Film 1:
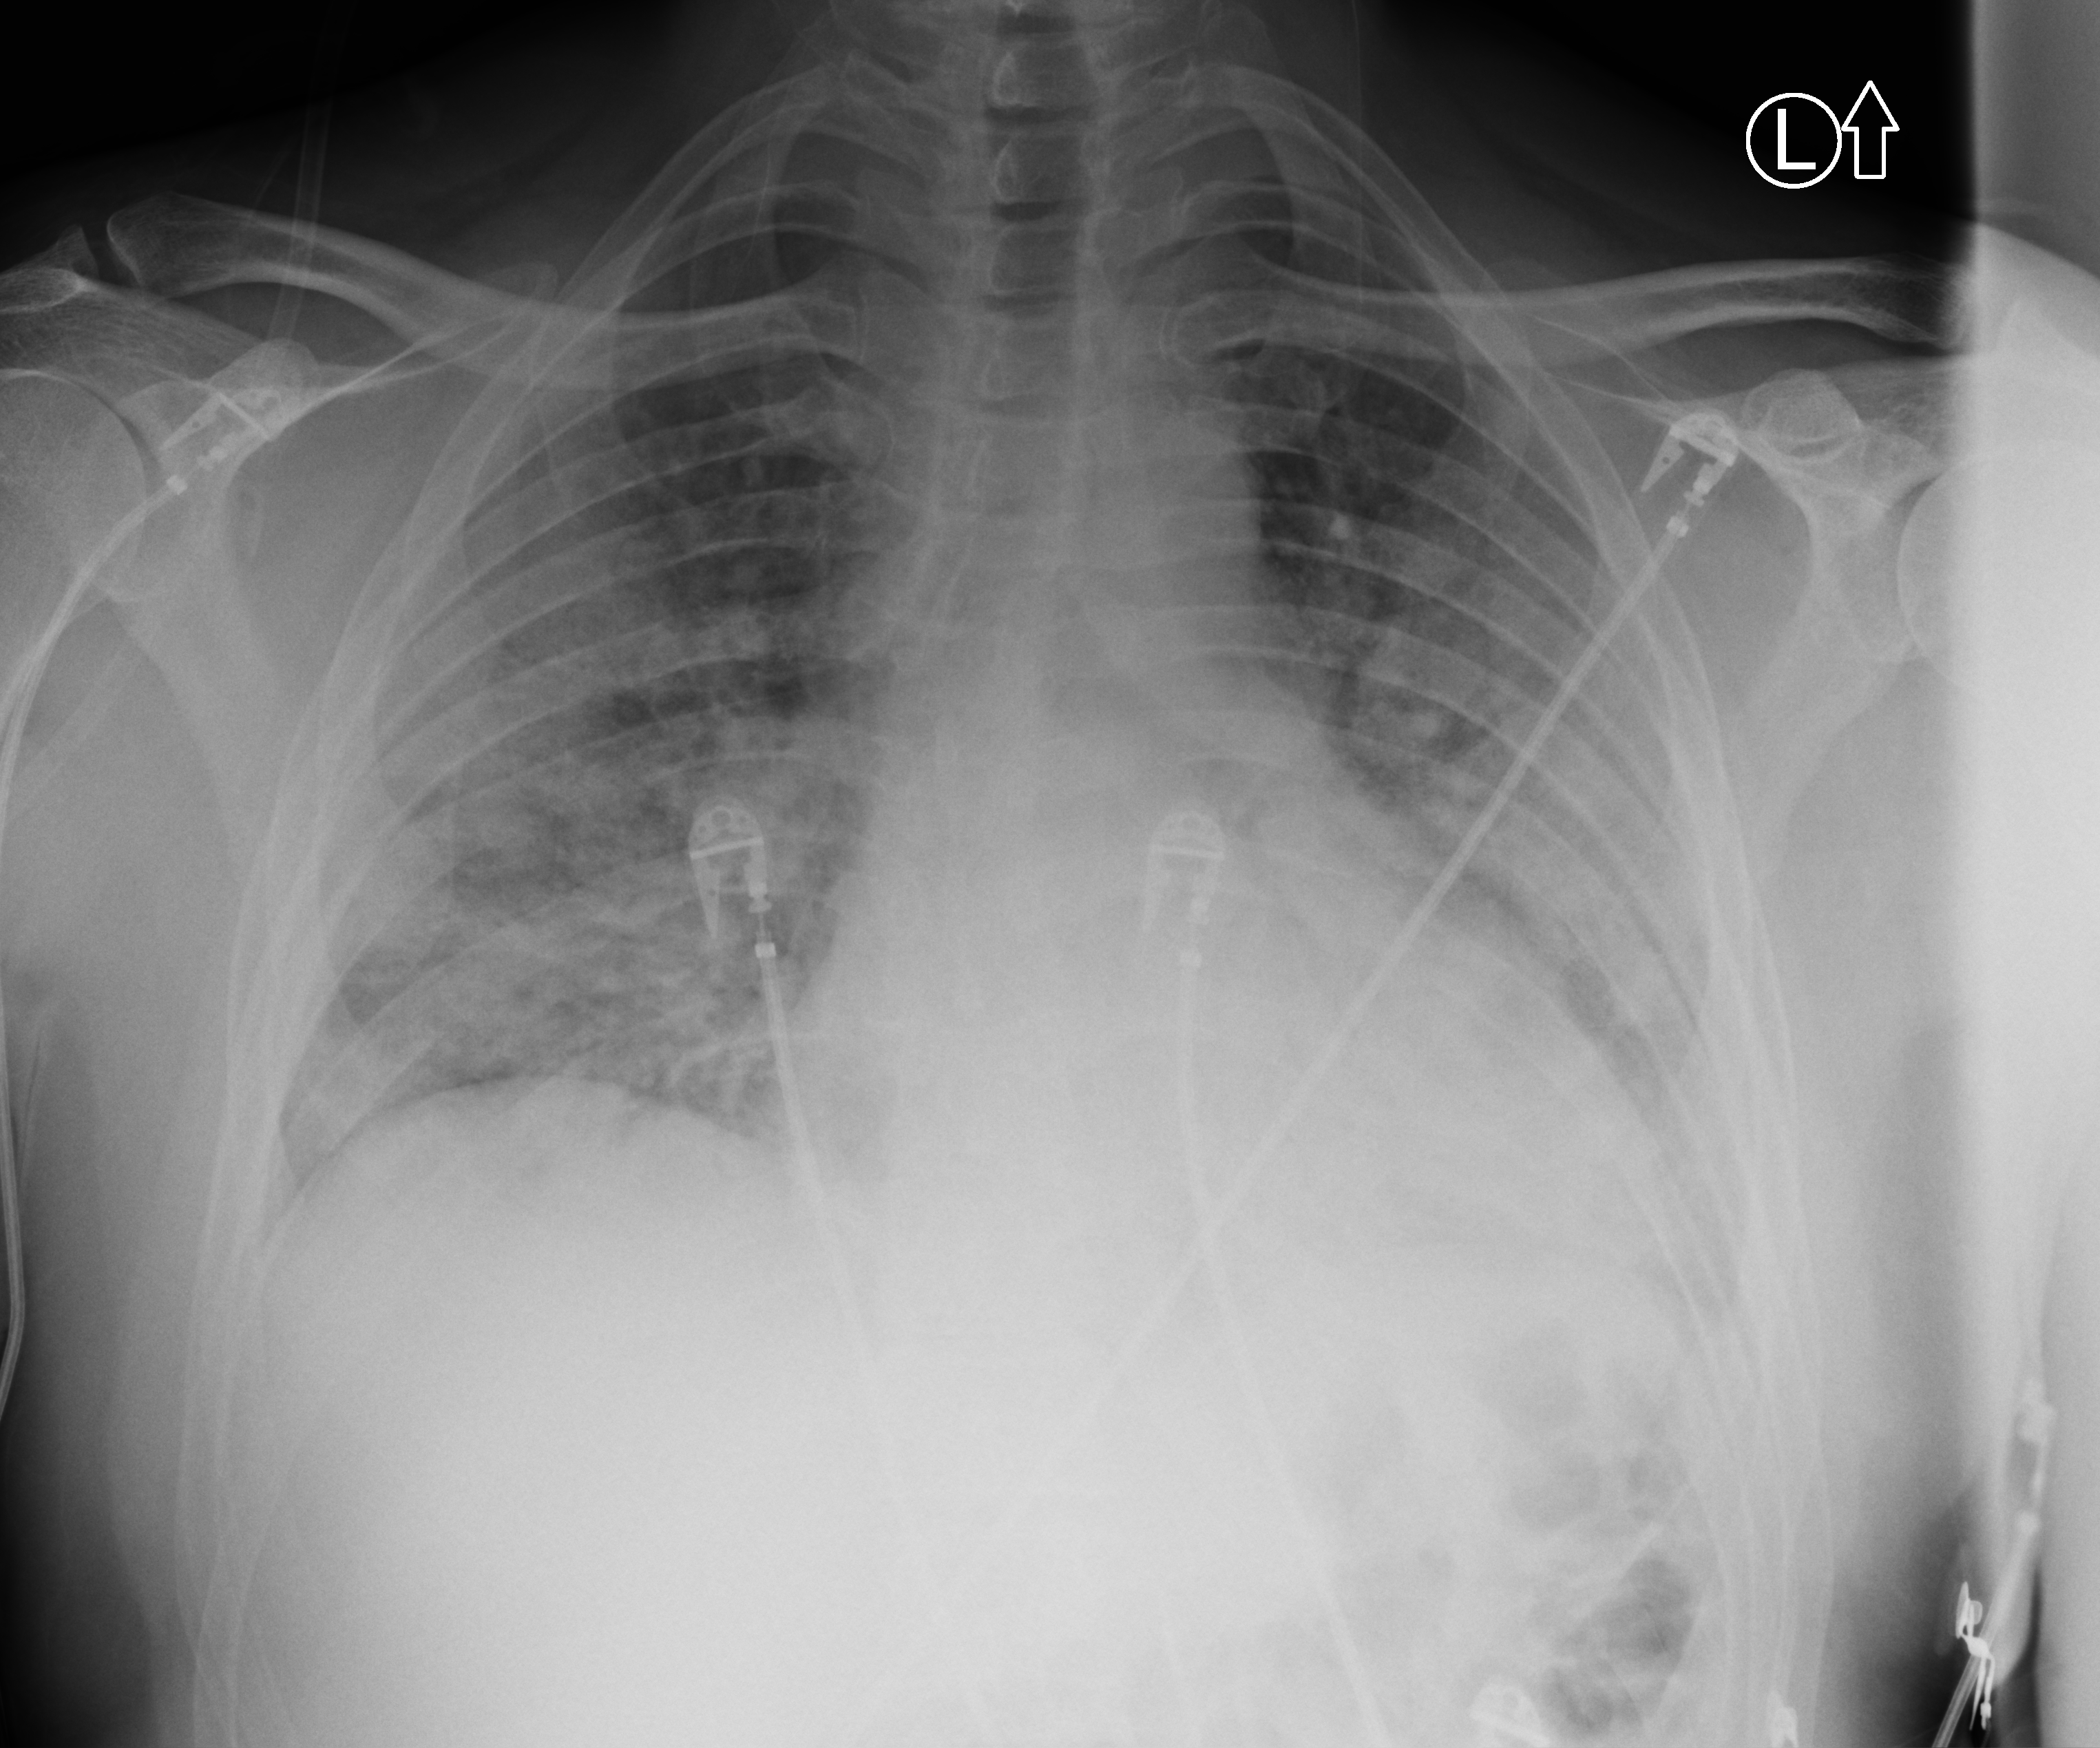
Chest X-ray, frontal view.
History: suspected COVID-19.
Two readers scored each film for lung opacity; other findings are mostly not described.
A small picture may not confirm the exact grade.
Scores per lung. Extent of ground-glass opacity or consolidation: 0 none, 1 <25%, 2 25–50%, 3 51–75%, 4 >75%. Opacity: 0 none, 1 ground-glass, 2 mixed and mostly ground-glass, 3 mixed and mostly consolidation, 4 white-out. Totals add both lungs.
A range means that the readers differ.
Right lung extent 3, opacity 2; left lung extent 3, opacity 2. Mean totals: extent 6 of 8, opacity 4 of 8.
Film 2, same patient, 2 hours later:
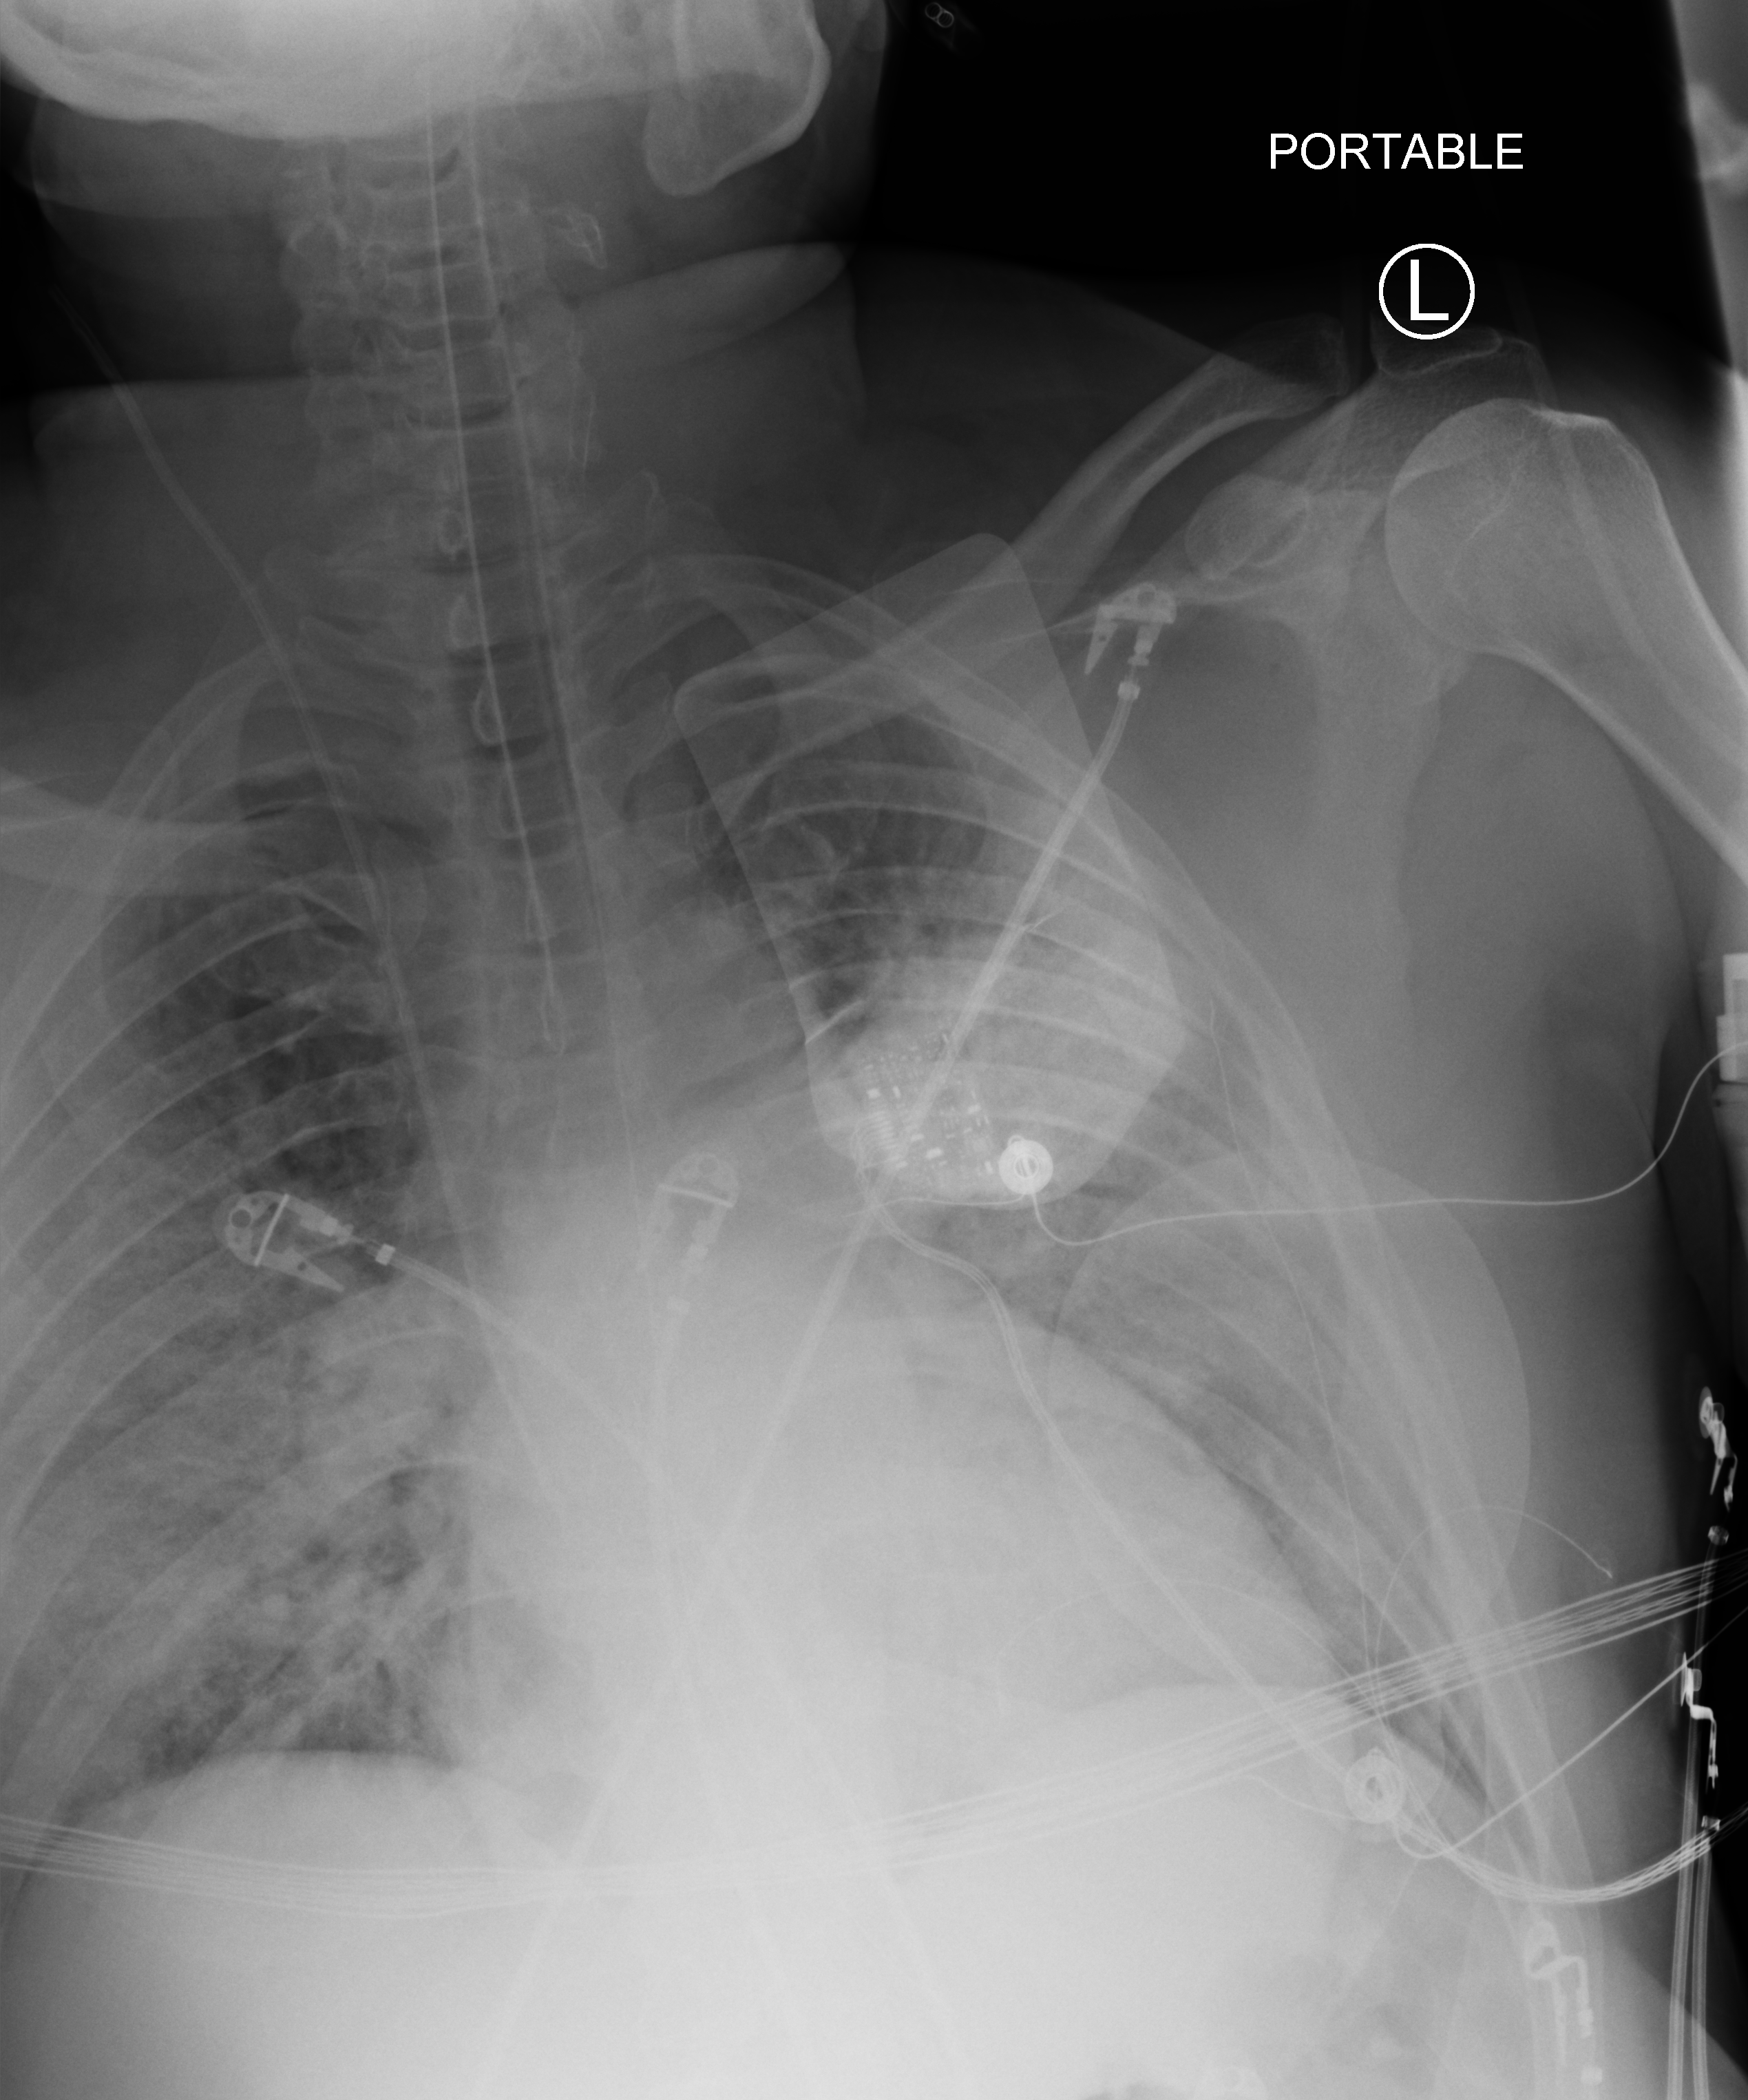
Right lung extent 3–4, opacity 2; left lung extent 3–4, opacity 2. Mean totals: extent 7 of 8, opacity 4 of 8.
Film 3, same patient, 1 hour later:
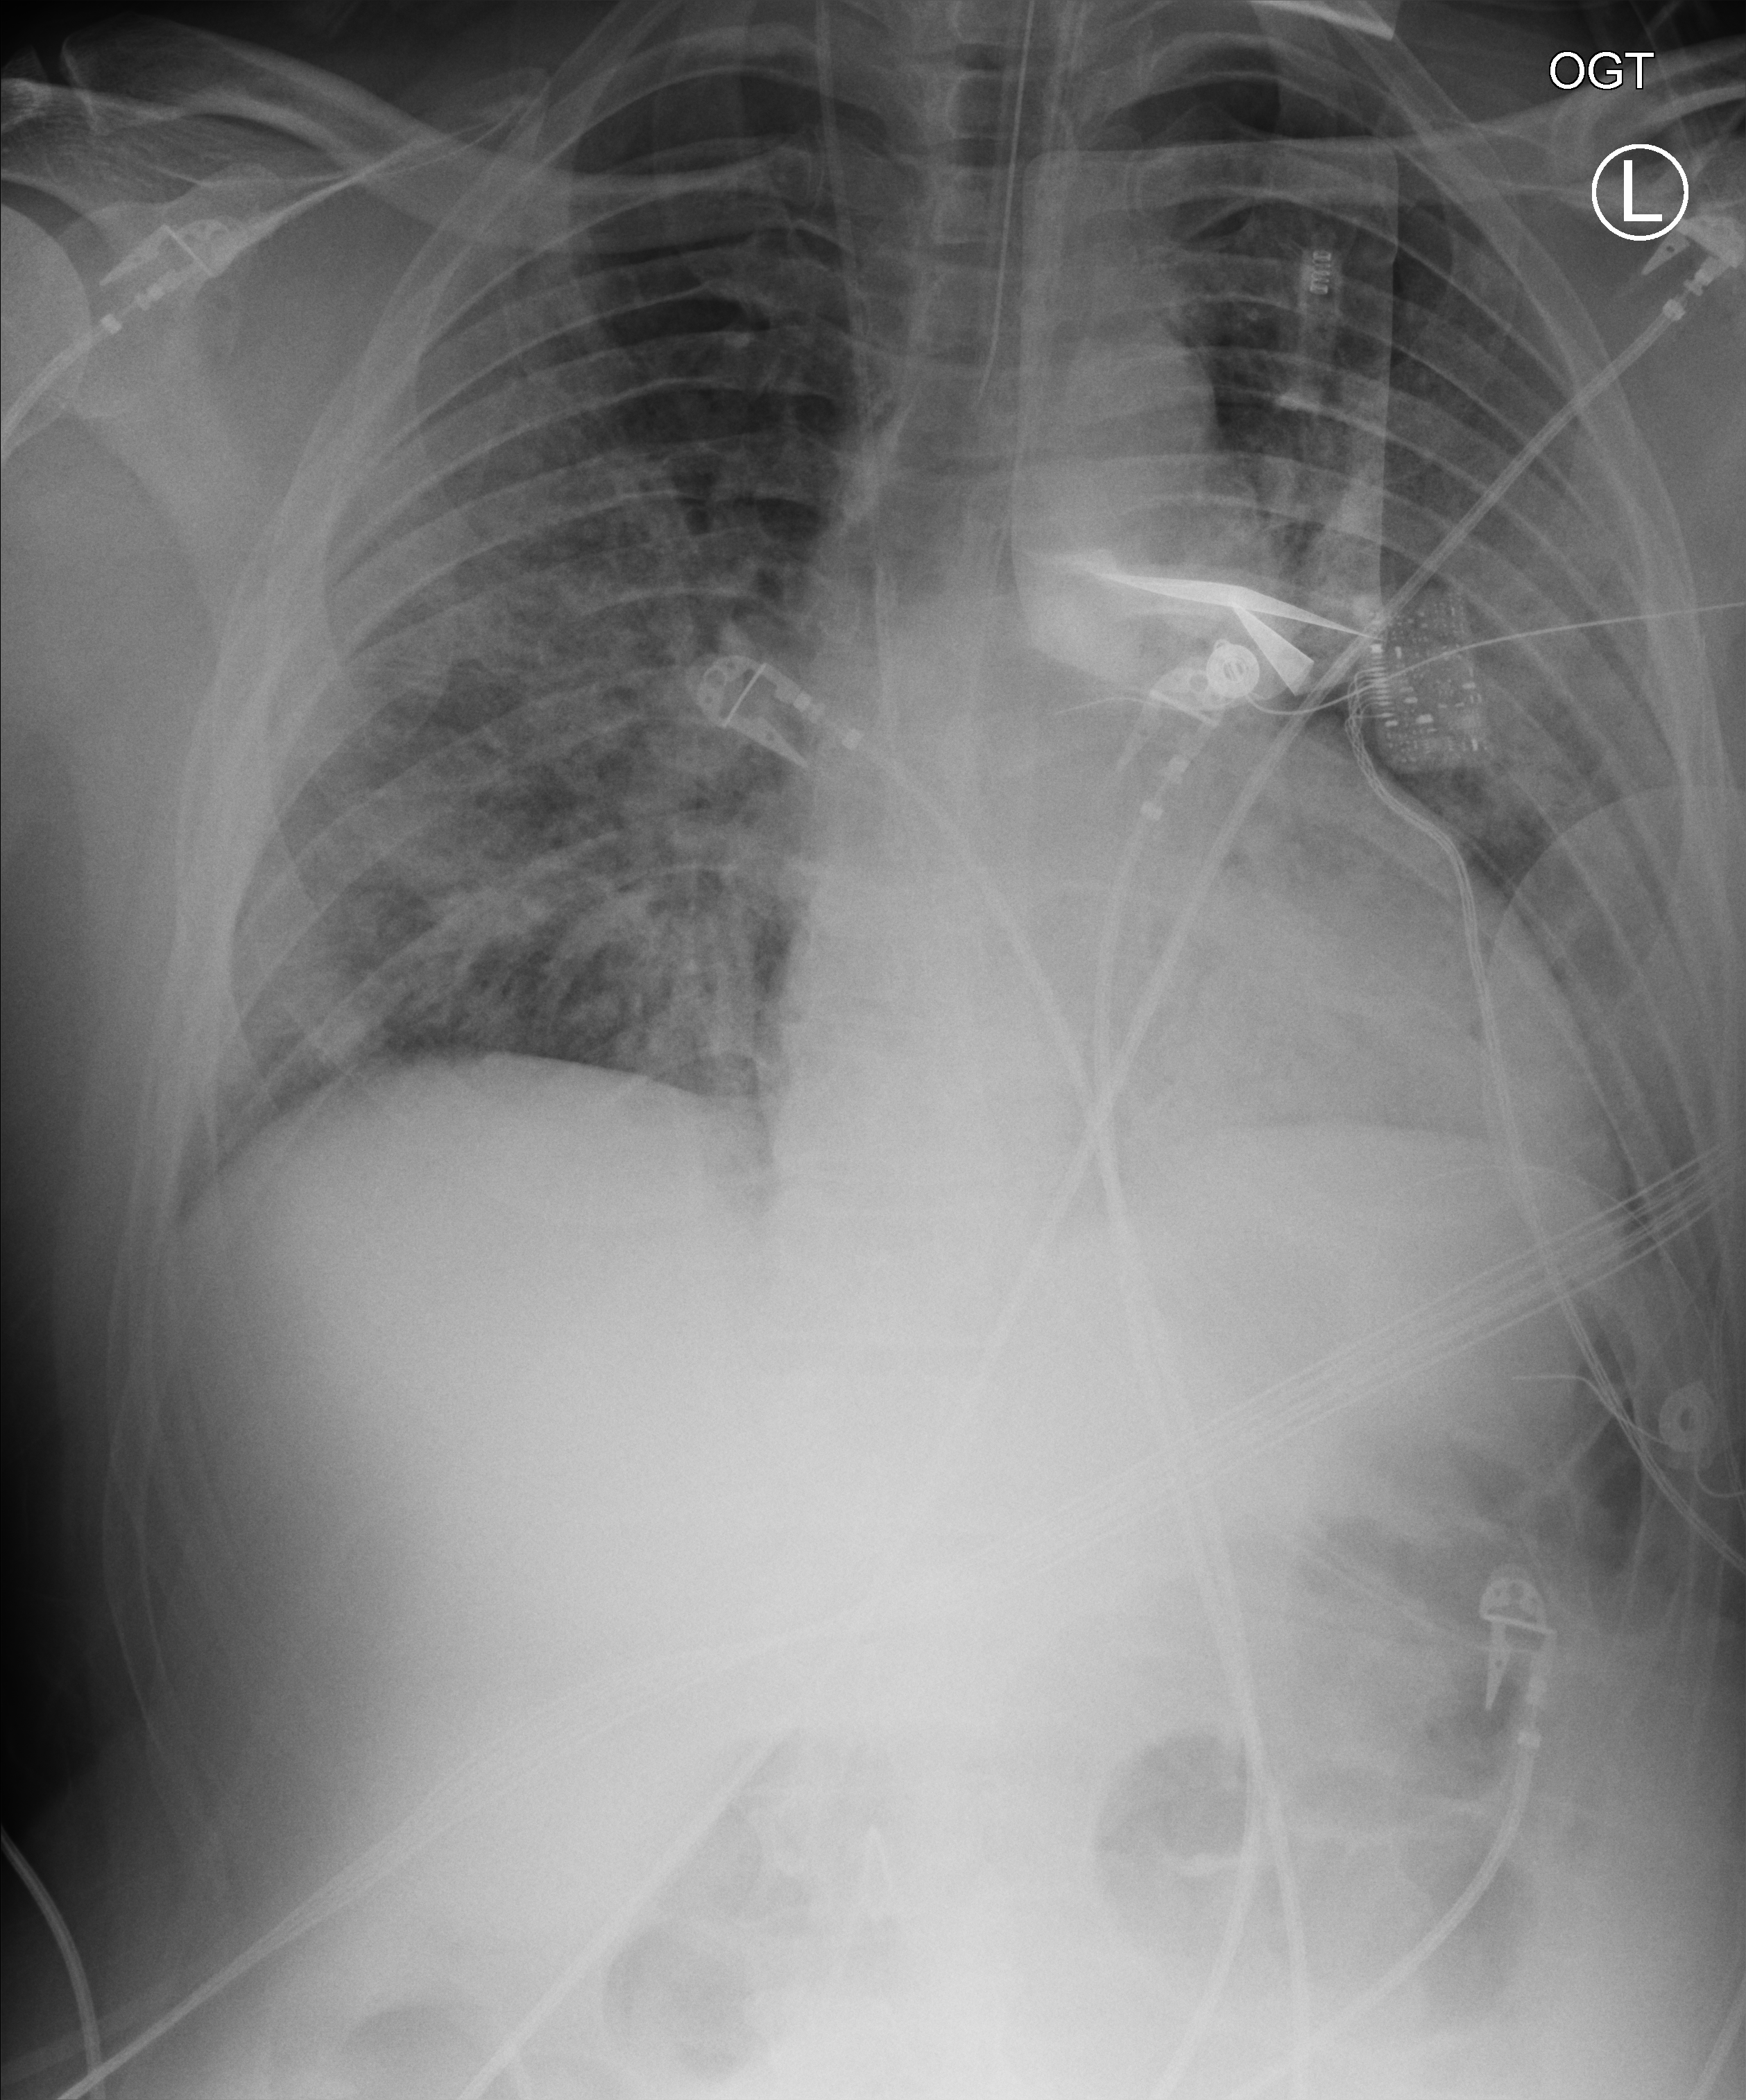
Right lung extent 3, opacity 2; left lung extent 3, opacity 2. Mean totals: extent 6 of 8, opacity 4 of 8.
The first and last films have the same mean total extent, 6 of 8.